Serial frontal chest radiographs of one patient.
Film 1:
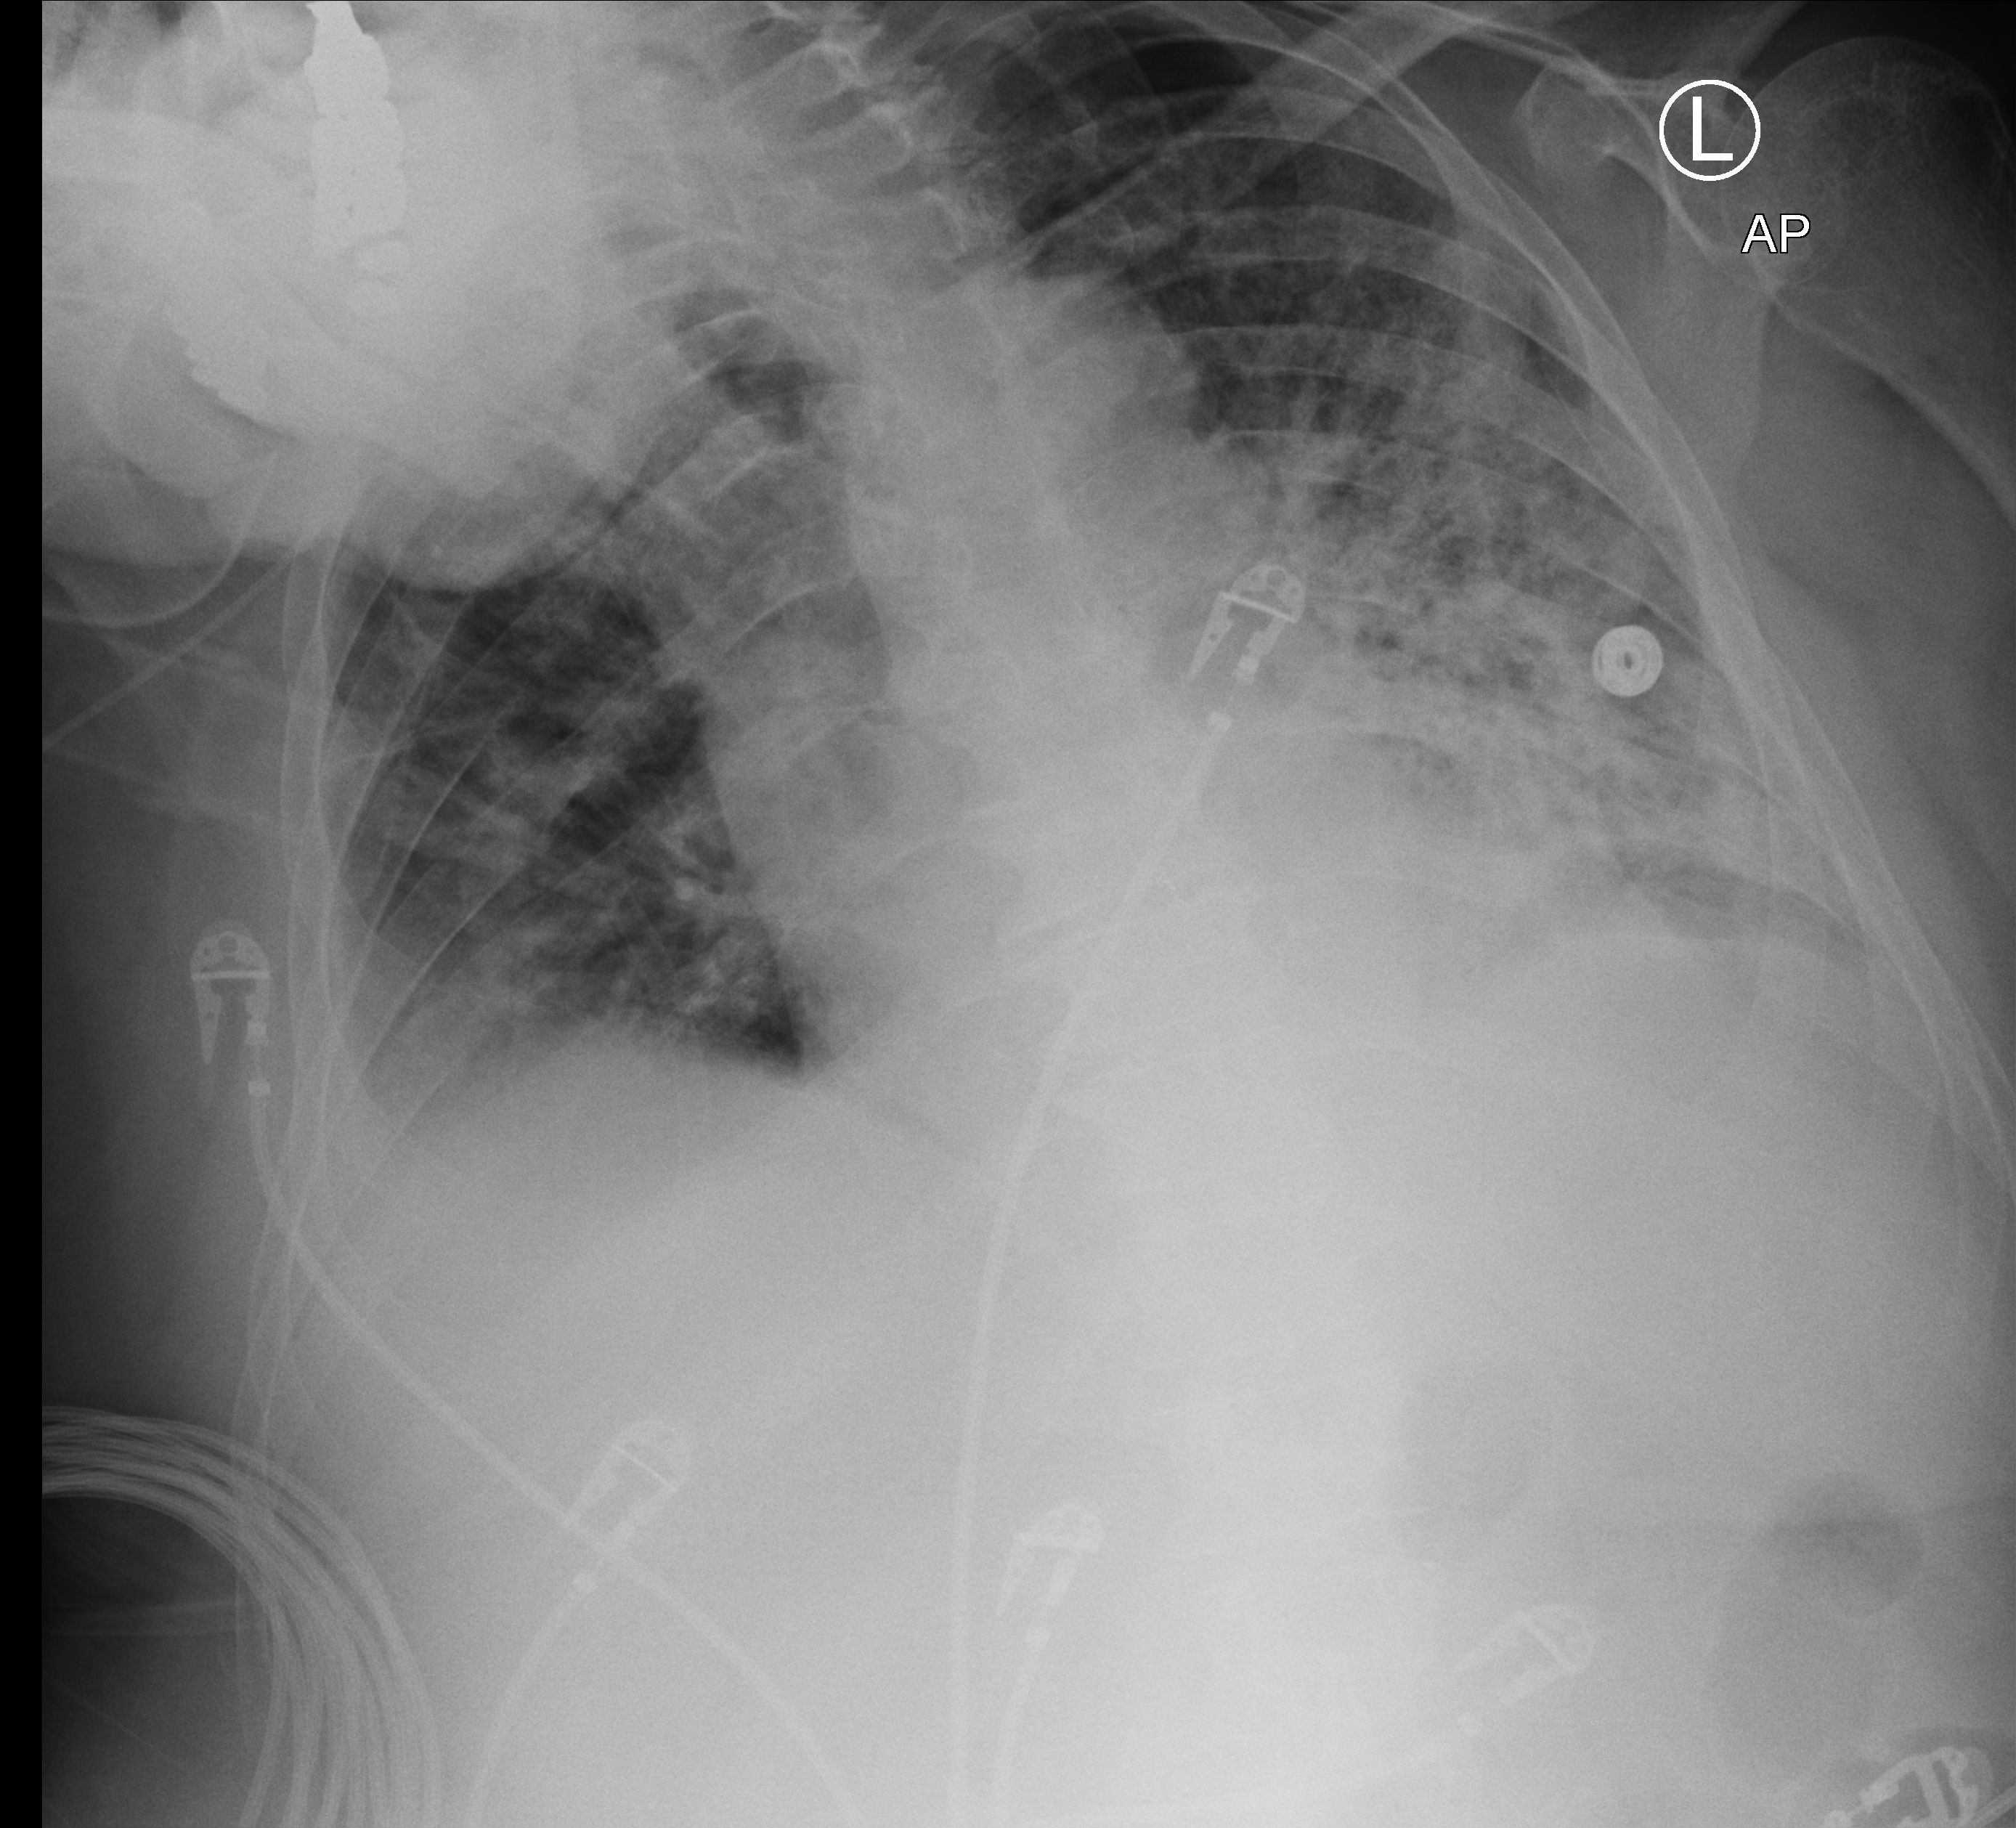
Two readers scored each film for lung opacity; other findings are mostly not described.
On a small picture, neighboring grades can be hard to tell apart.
Right lung: mixed opacity, mostly ground-glass, involving 51–100% (readers differ). Left lung: mixed opacity, mostly consolidation, involving over 75%.
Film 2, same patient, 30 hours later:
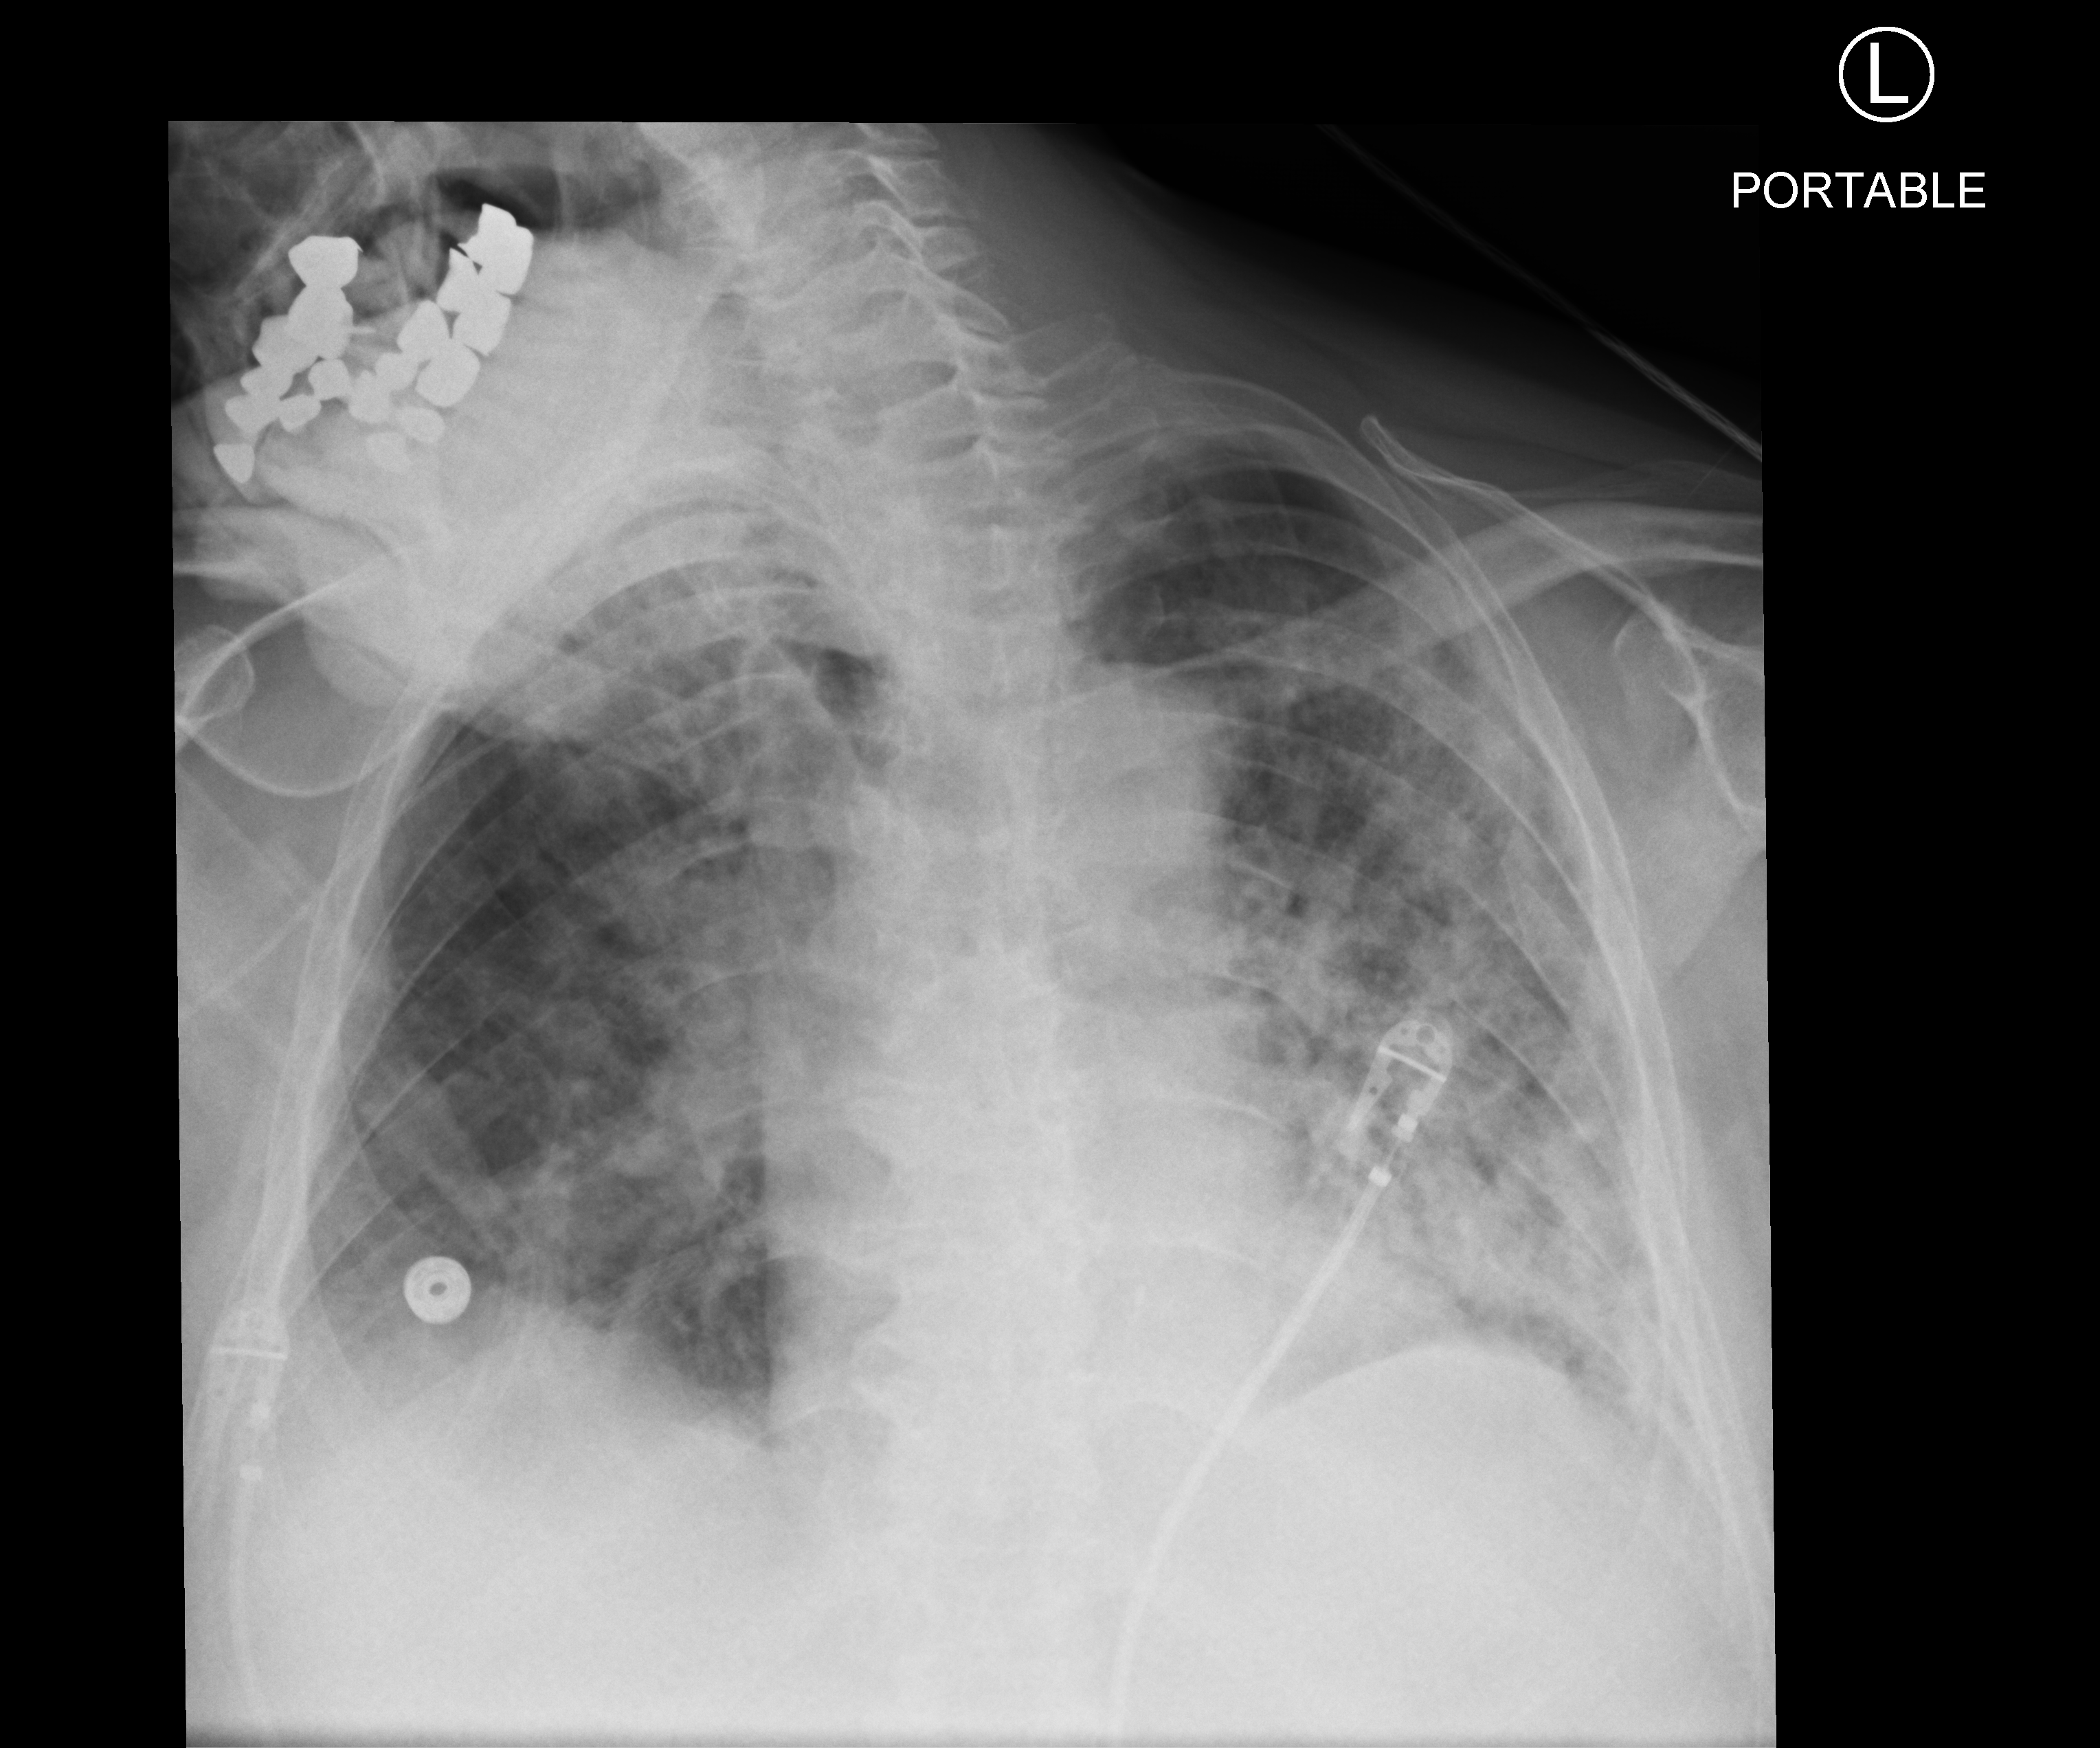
Right lung: mixed opacity, mostly consolidation, involving over 75%. Left lung: mixed opacity, mostly consolidation, involving over 75%.
From the first film to the last, mean total extent rose from 7.5 to 8 of 8.